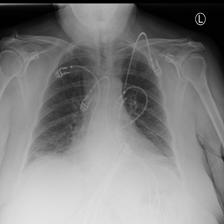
Frontal chest film.
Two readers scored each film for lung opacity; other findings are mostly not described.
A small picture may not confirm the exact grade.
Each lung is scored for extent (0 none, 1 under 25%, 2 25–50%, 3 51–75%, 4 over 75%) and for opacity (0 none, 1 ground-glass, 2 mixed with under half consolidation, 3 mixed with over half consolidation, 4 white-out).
{"reads": [{"right_extent": 1, "right_opacity": 1, "left_extent": 1, "left_opacity": 1}, {"right_extent": 1, "right_opacity": 1, "left_extent": 1, "left_opacity": 3}]}